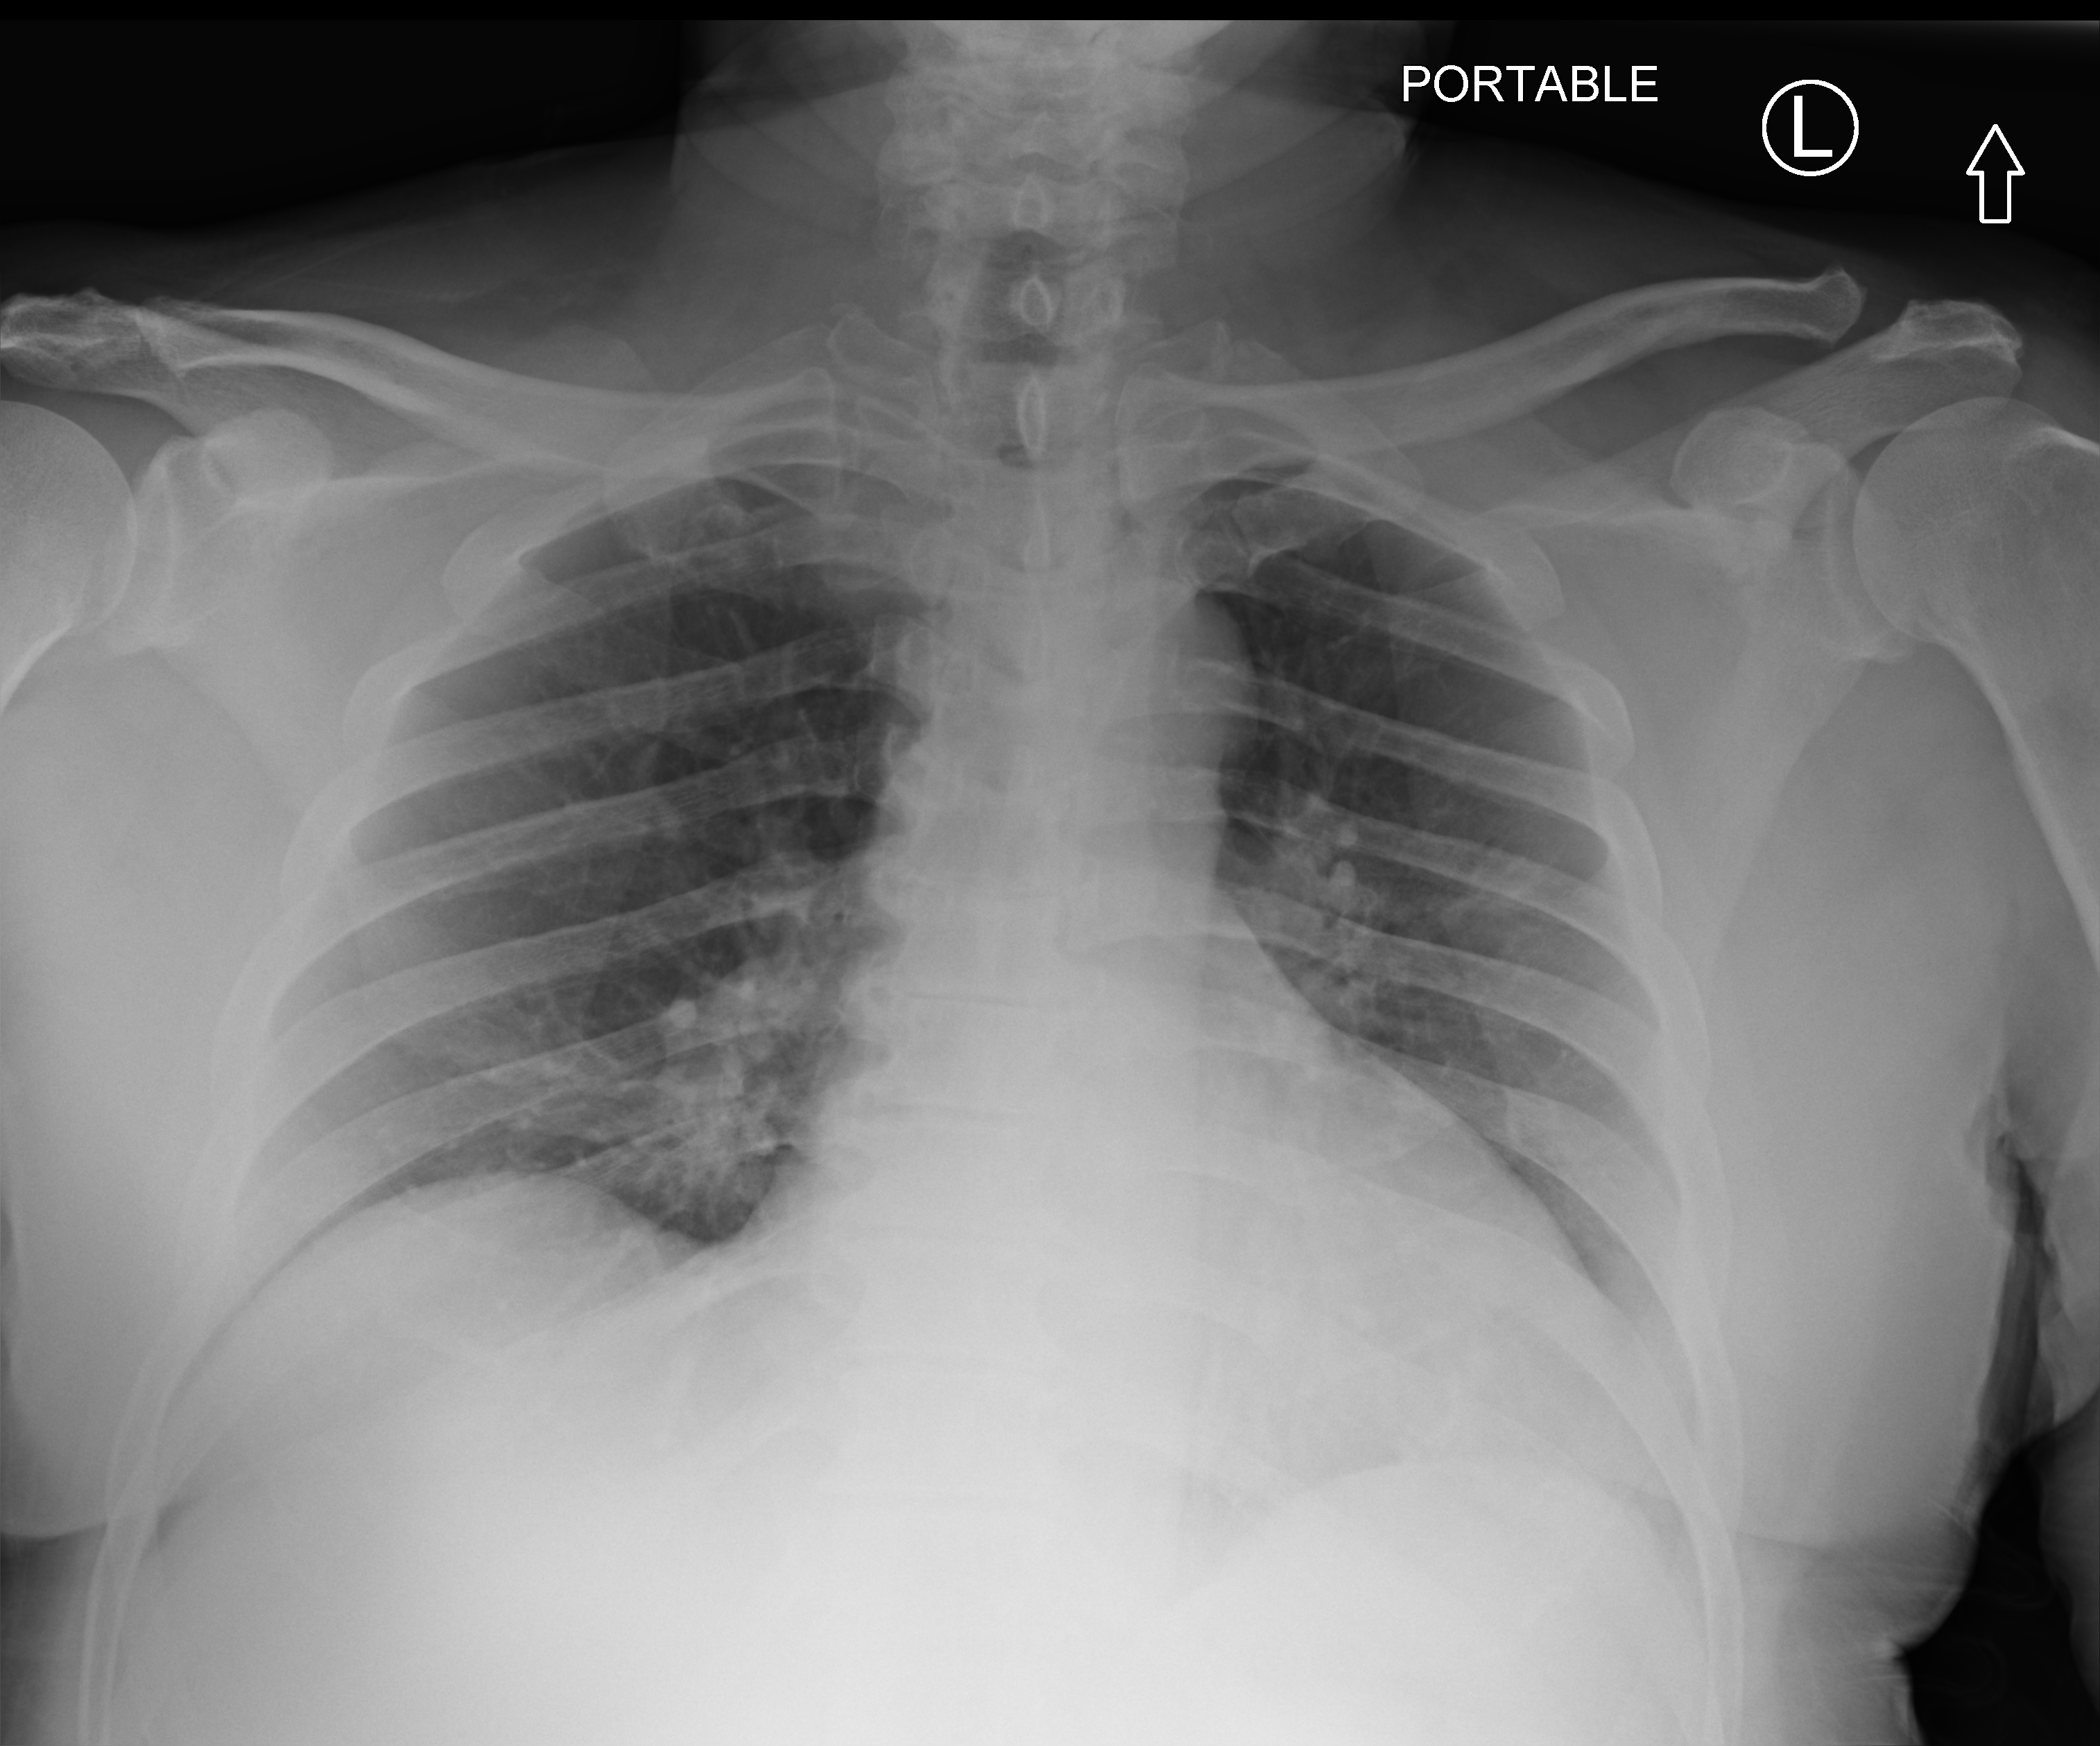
Frontal chest radiograph.
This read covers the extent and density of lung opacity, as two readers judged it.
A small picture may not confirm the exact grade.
Right lung: clear to one reader; ground-glass opacity involving under 25% to the other. Left lung: clear to one reader; ground-glass opacity involving under 25% to the other.